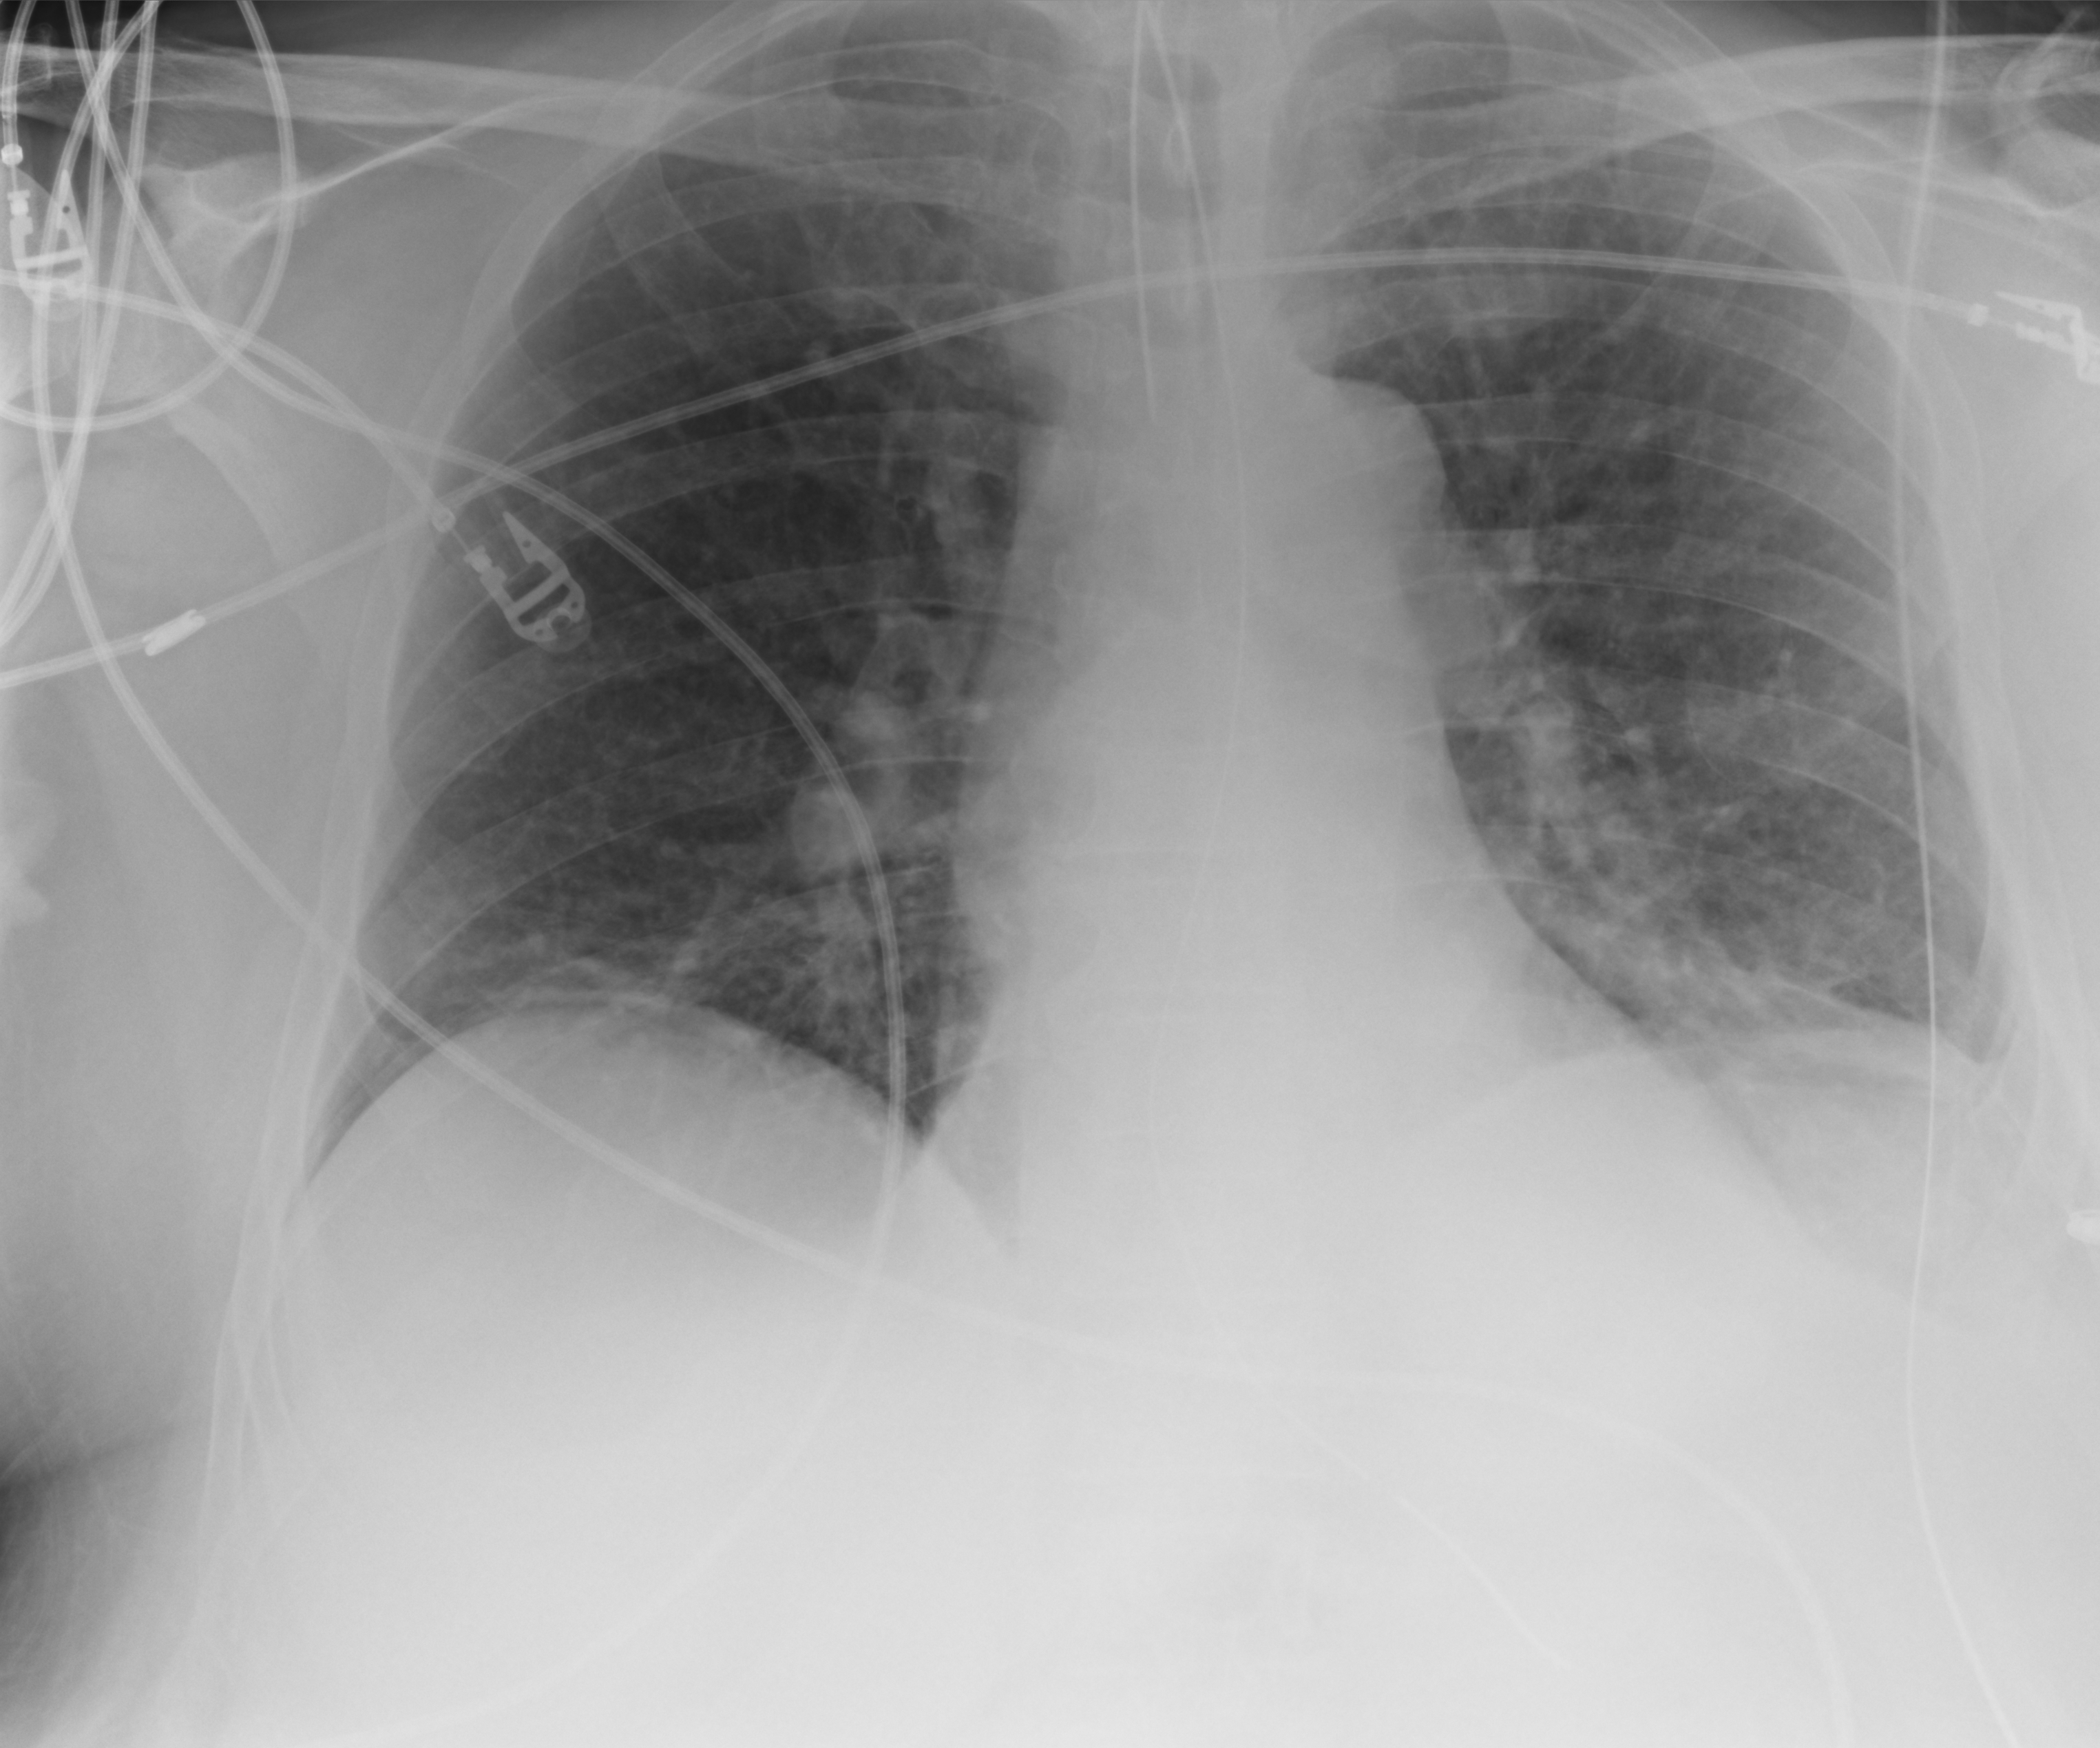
Chest X-ray, frontal view.
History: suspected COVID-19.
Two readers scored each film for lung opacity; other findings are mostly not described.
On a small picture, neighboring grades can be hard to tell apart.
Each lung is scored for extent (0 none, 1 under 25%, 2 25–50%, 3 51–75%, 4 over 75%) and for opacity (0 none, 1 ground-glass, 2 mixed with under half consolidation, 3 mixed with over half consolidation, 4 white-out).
Reader 1: extent right 1, left 1 (total 2); opacity right 1, left 1 (total 2).
Reader 2: extent right 1, left 1 (total 2); opacity right 1, left 2 (total 3).